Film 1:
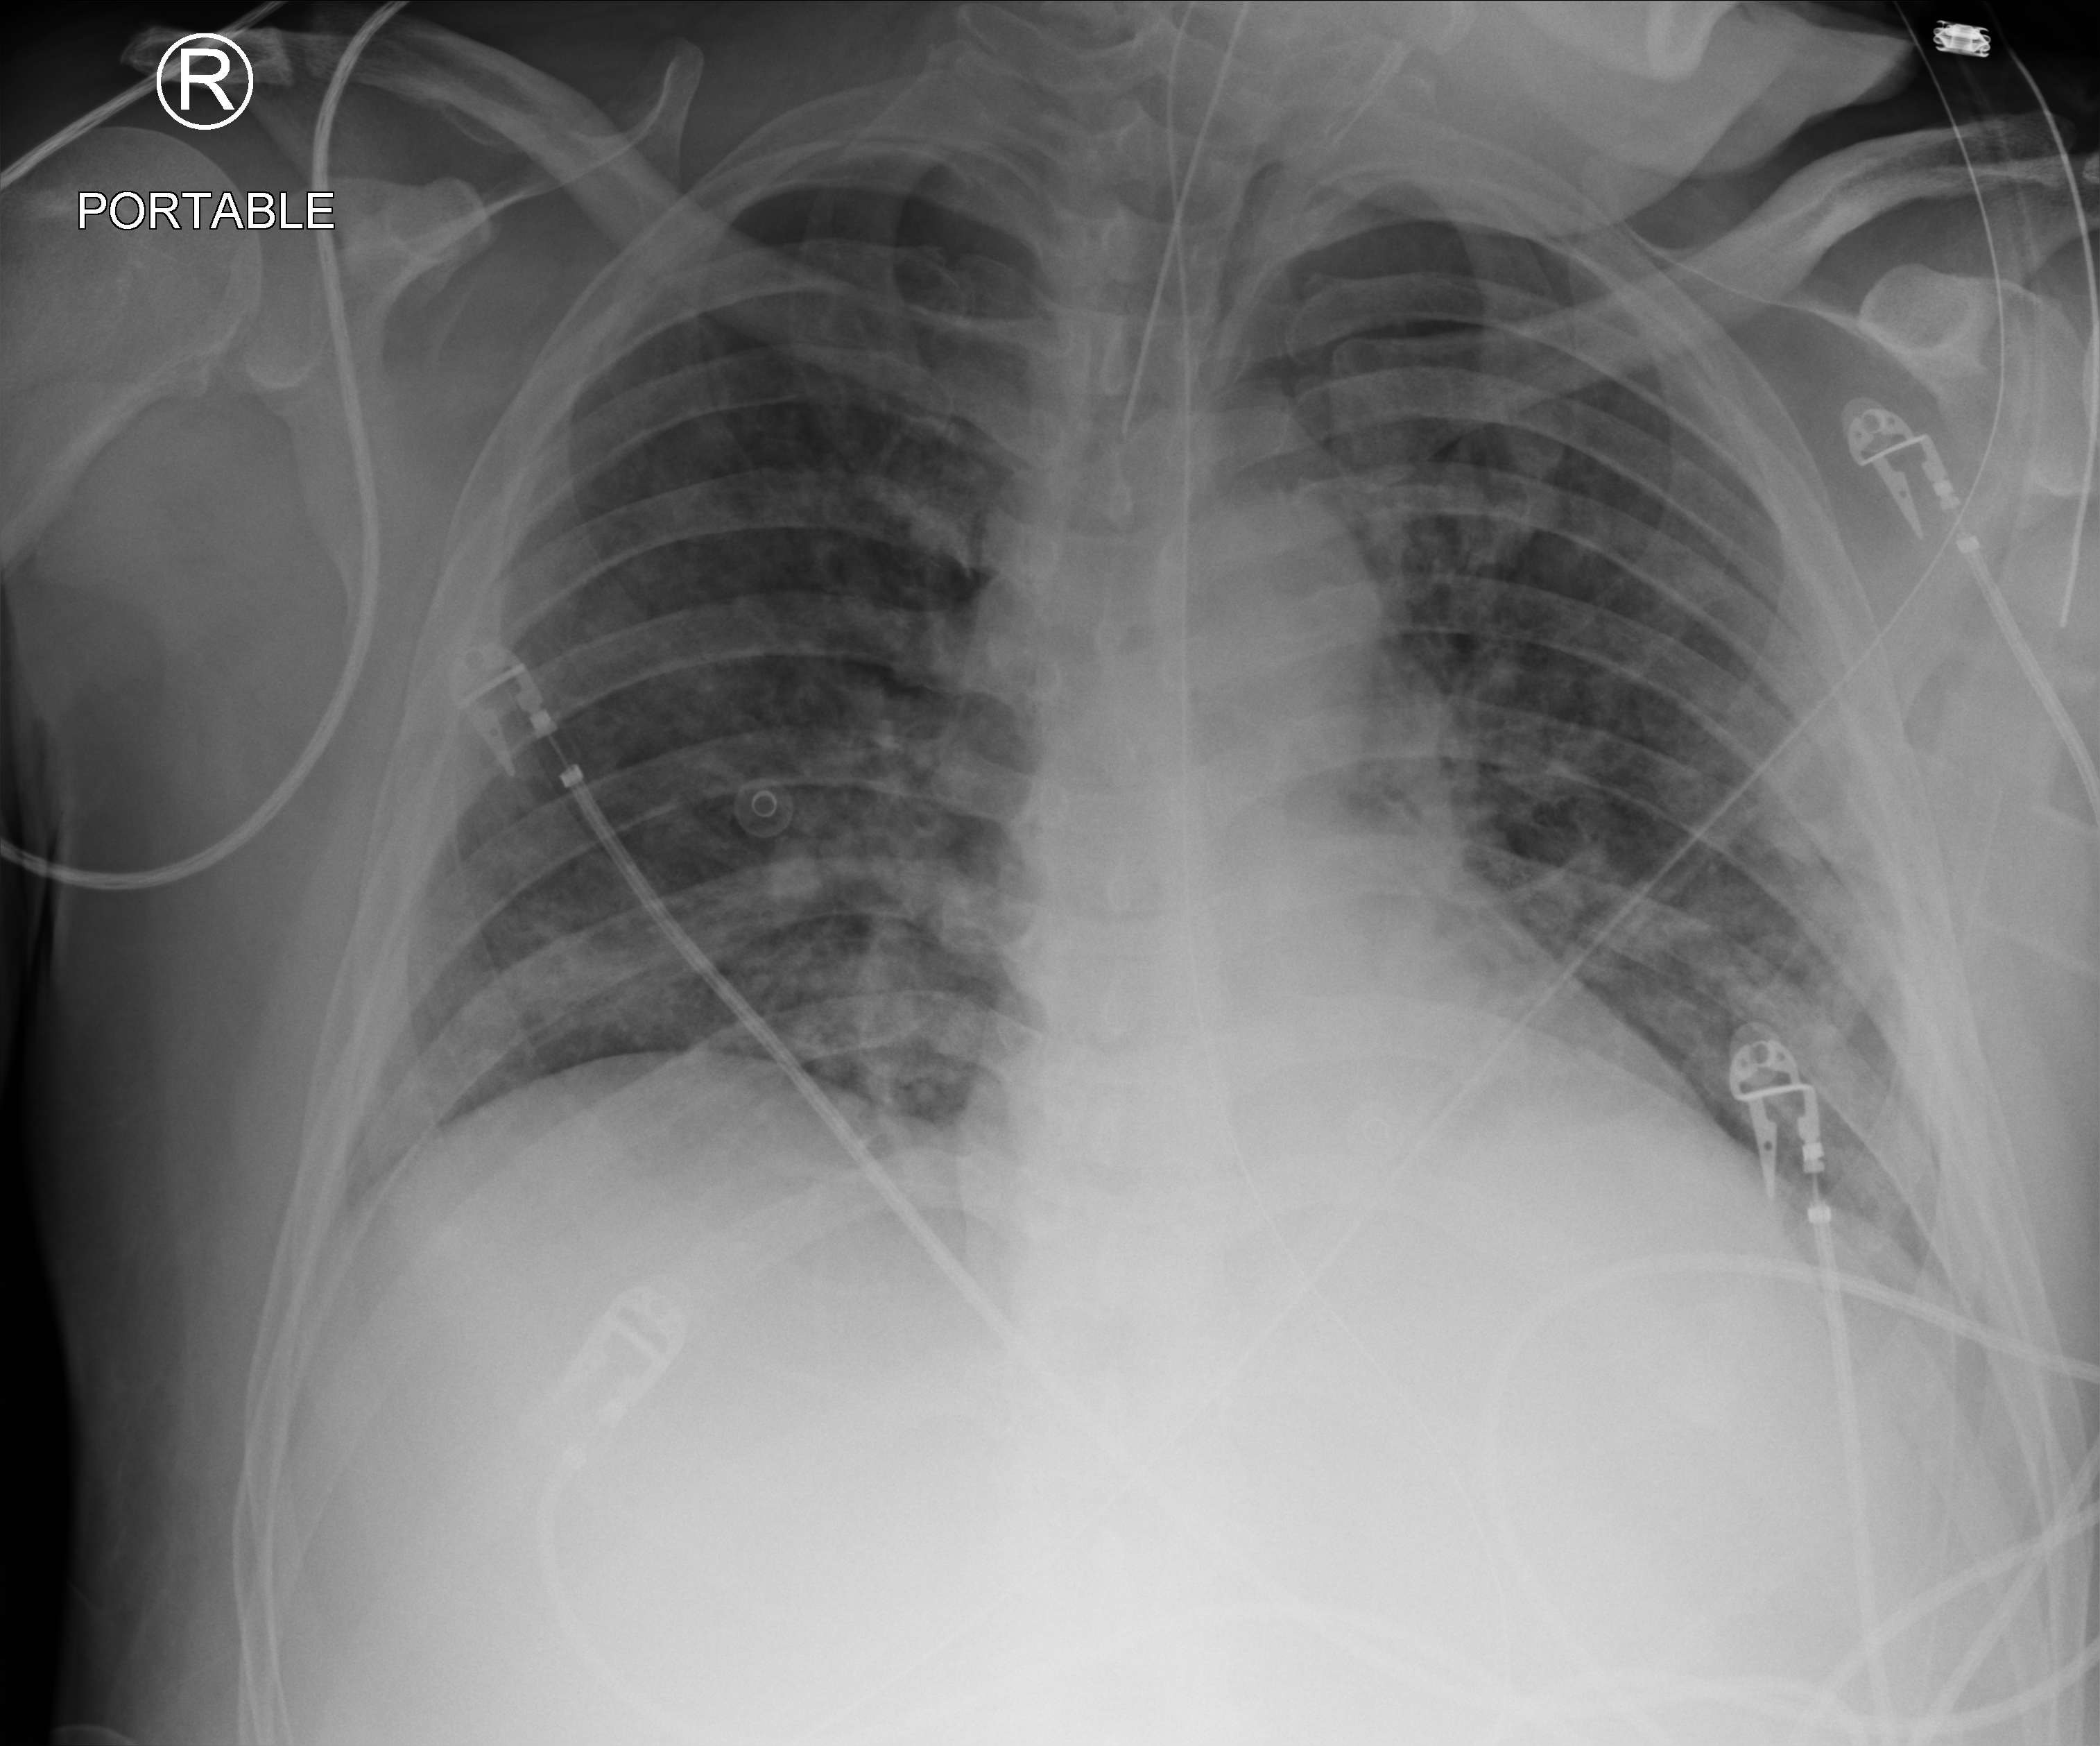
Frontal chest radiograph.
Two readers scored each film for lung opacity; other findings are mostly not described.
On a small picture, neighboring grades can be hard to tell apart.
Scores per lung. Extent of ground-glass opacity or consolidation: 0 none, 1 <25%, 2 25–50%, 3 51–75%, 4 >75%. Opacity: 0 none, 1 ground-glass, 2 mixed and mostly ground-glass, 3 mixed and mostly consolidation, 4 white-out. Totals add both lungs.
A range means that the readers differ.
Right lung extent 2, opacity 1; left lung extent 2, opacity 1. Mean totals: extent 4 of 8, opacity 2 of 8.
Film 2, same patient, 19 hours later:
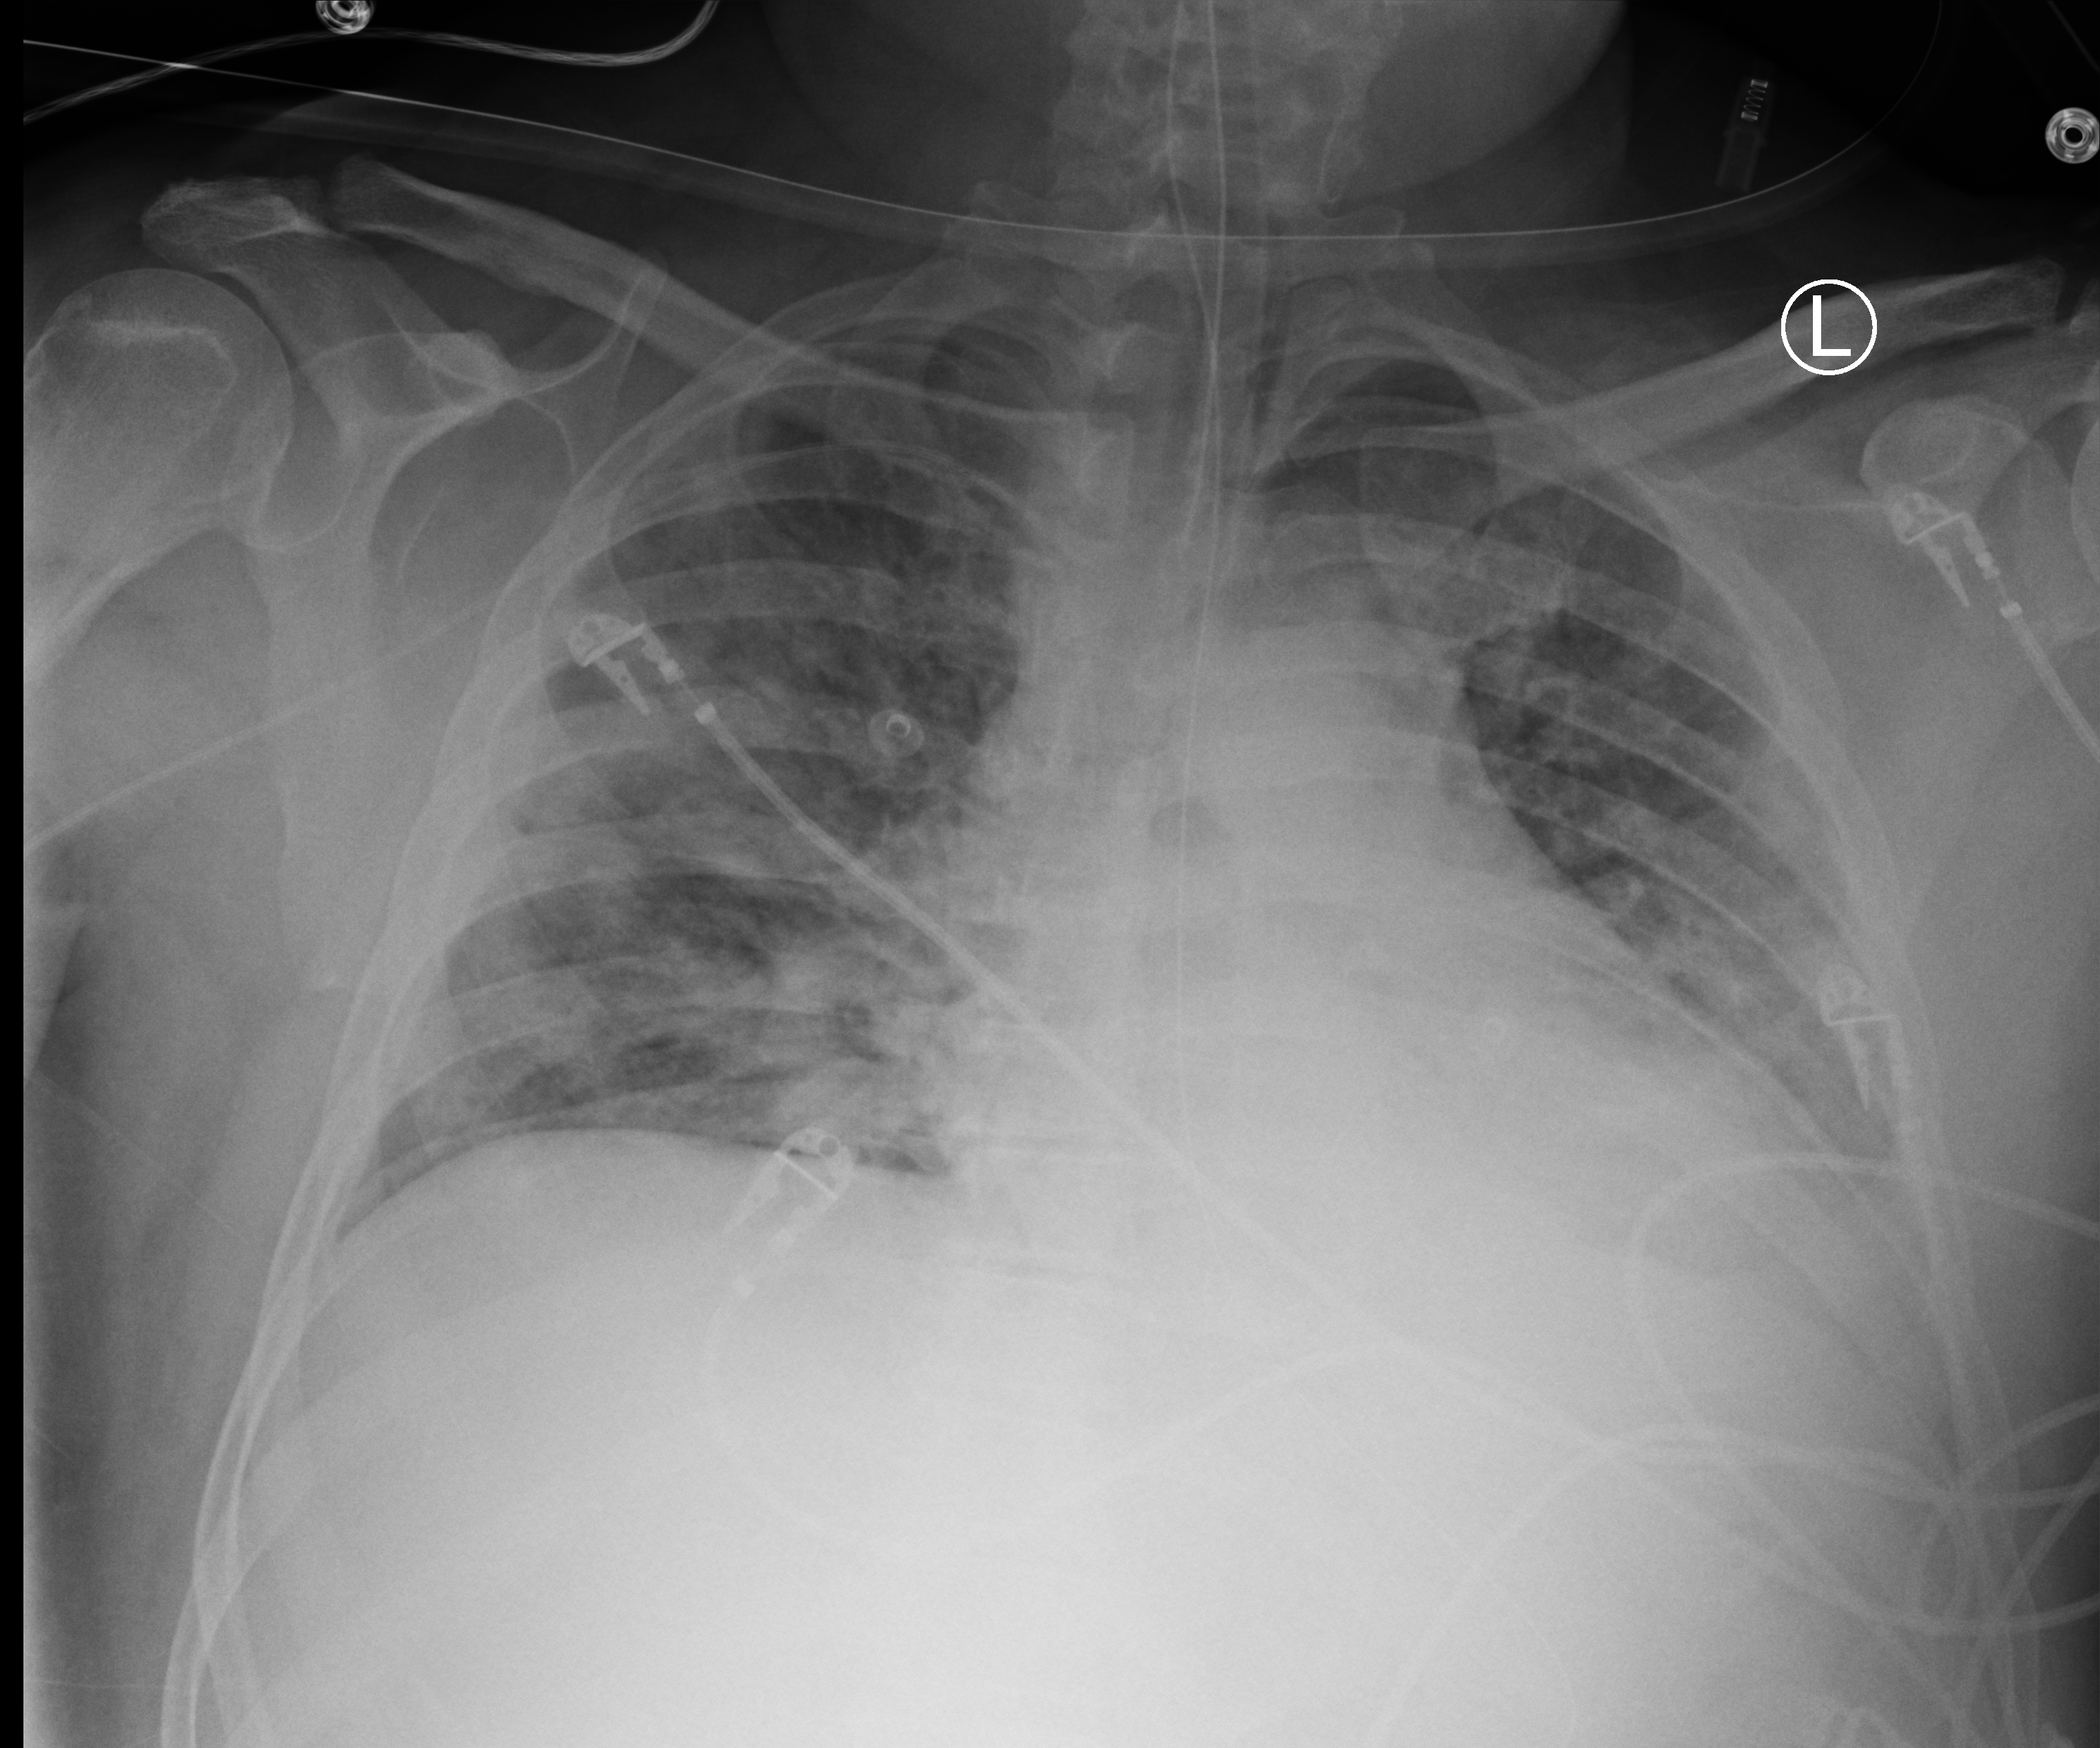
Right lung extent 3, opacity 1–2; left lung extent 2–3, opacity 1–2. Mean totals: extent 5.5 of 8, opacity 3 of 8.
From the first film to the last, mean total extent rose from 4 to 5.5 of 8.